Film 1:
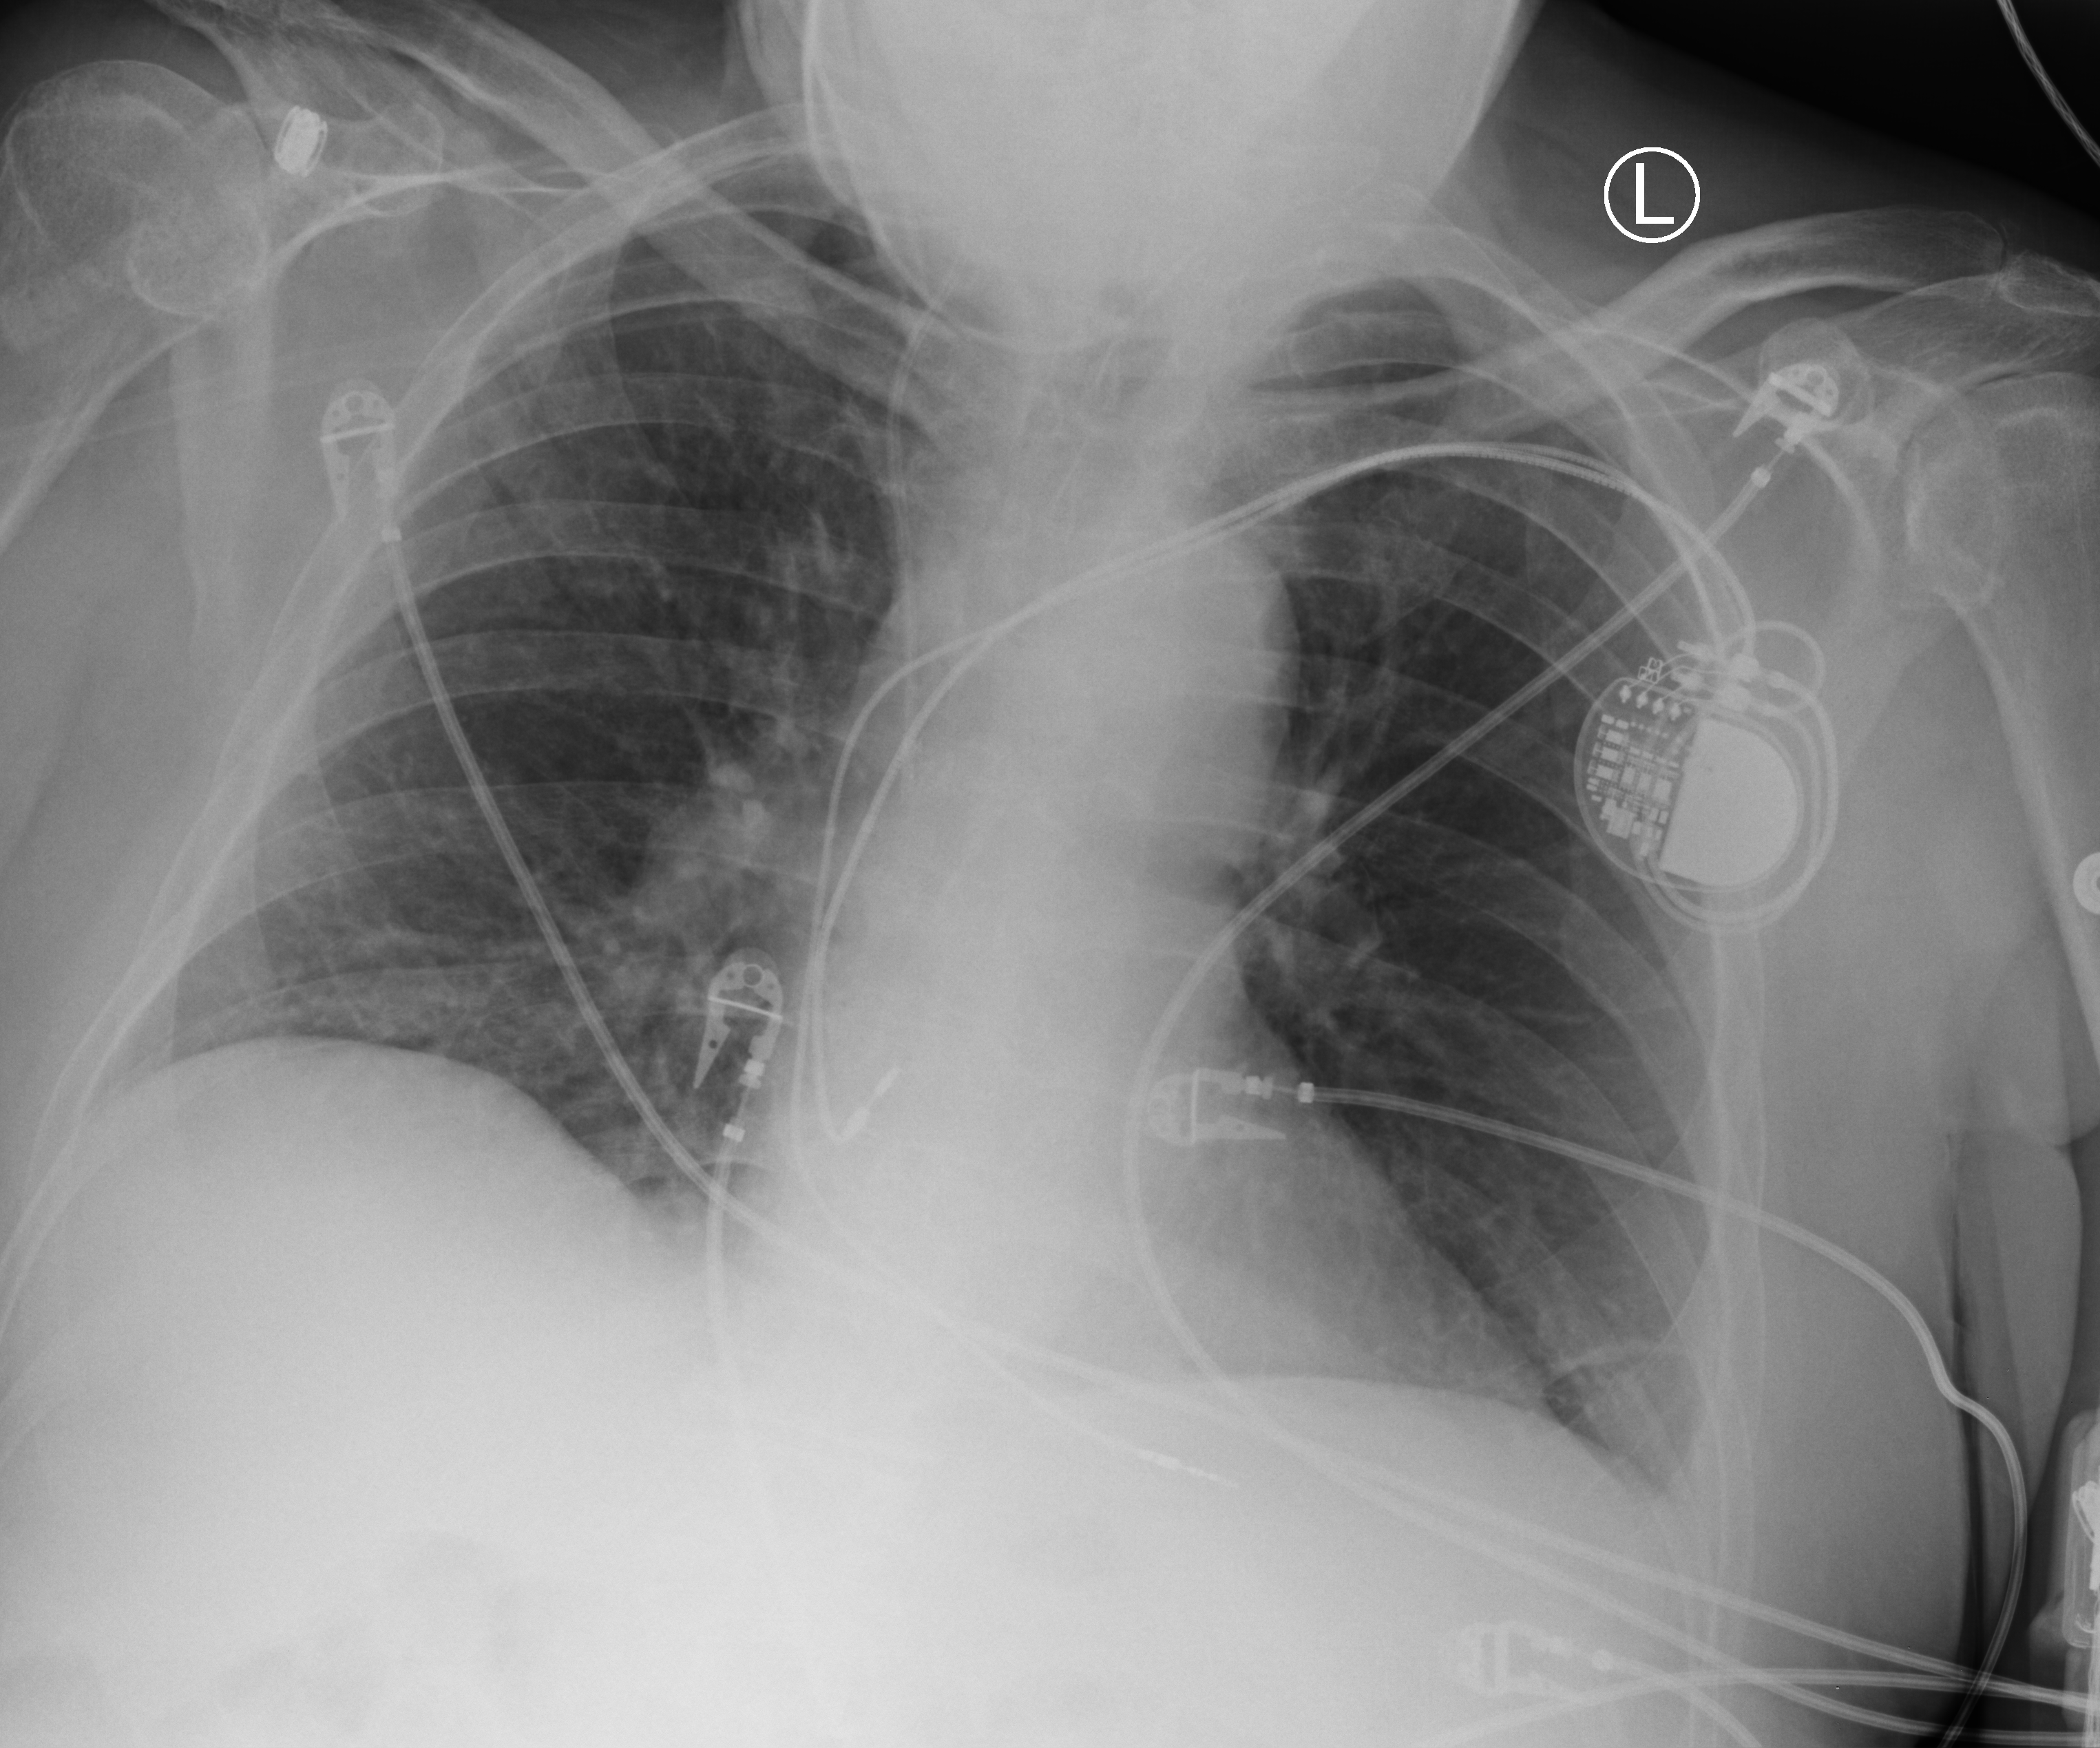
Frontal chest radiograph.
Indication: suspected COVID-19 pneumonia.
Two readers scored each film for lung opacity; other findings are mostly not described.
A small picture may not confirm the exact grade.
Right lung: ground-glass opacity, involving under 25%. Left lung: clear.
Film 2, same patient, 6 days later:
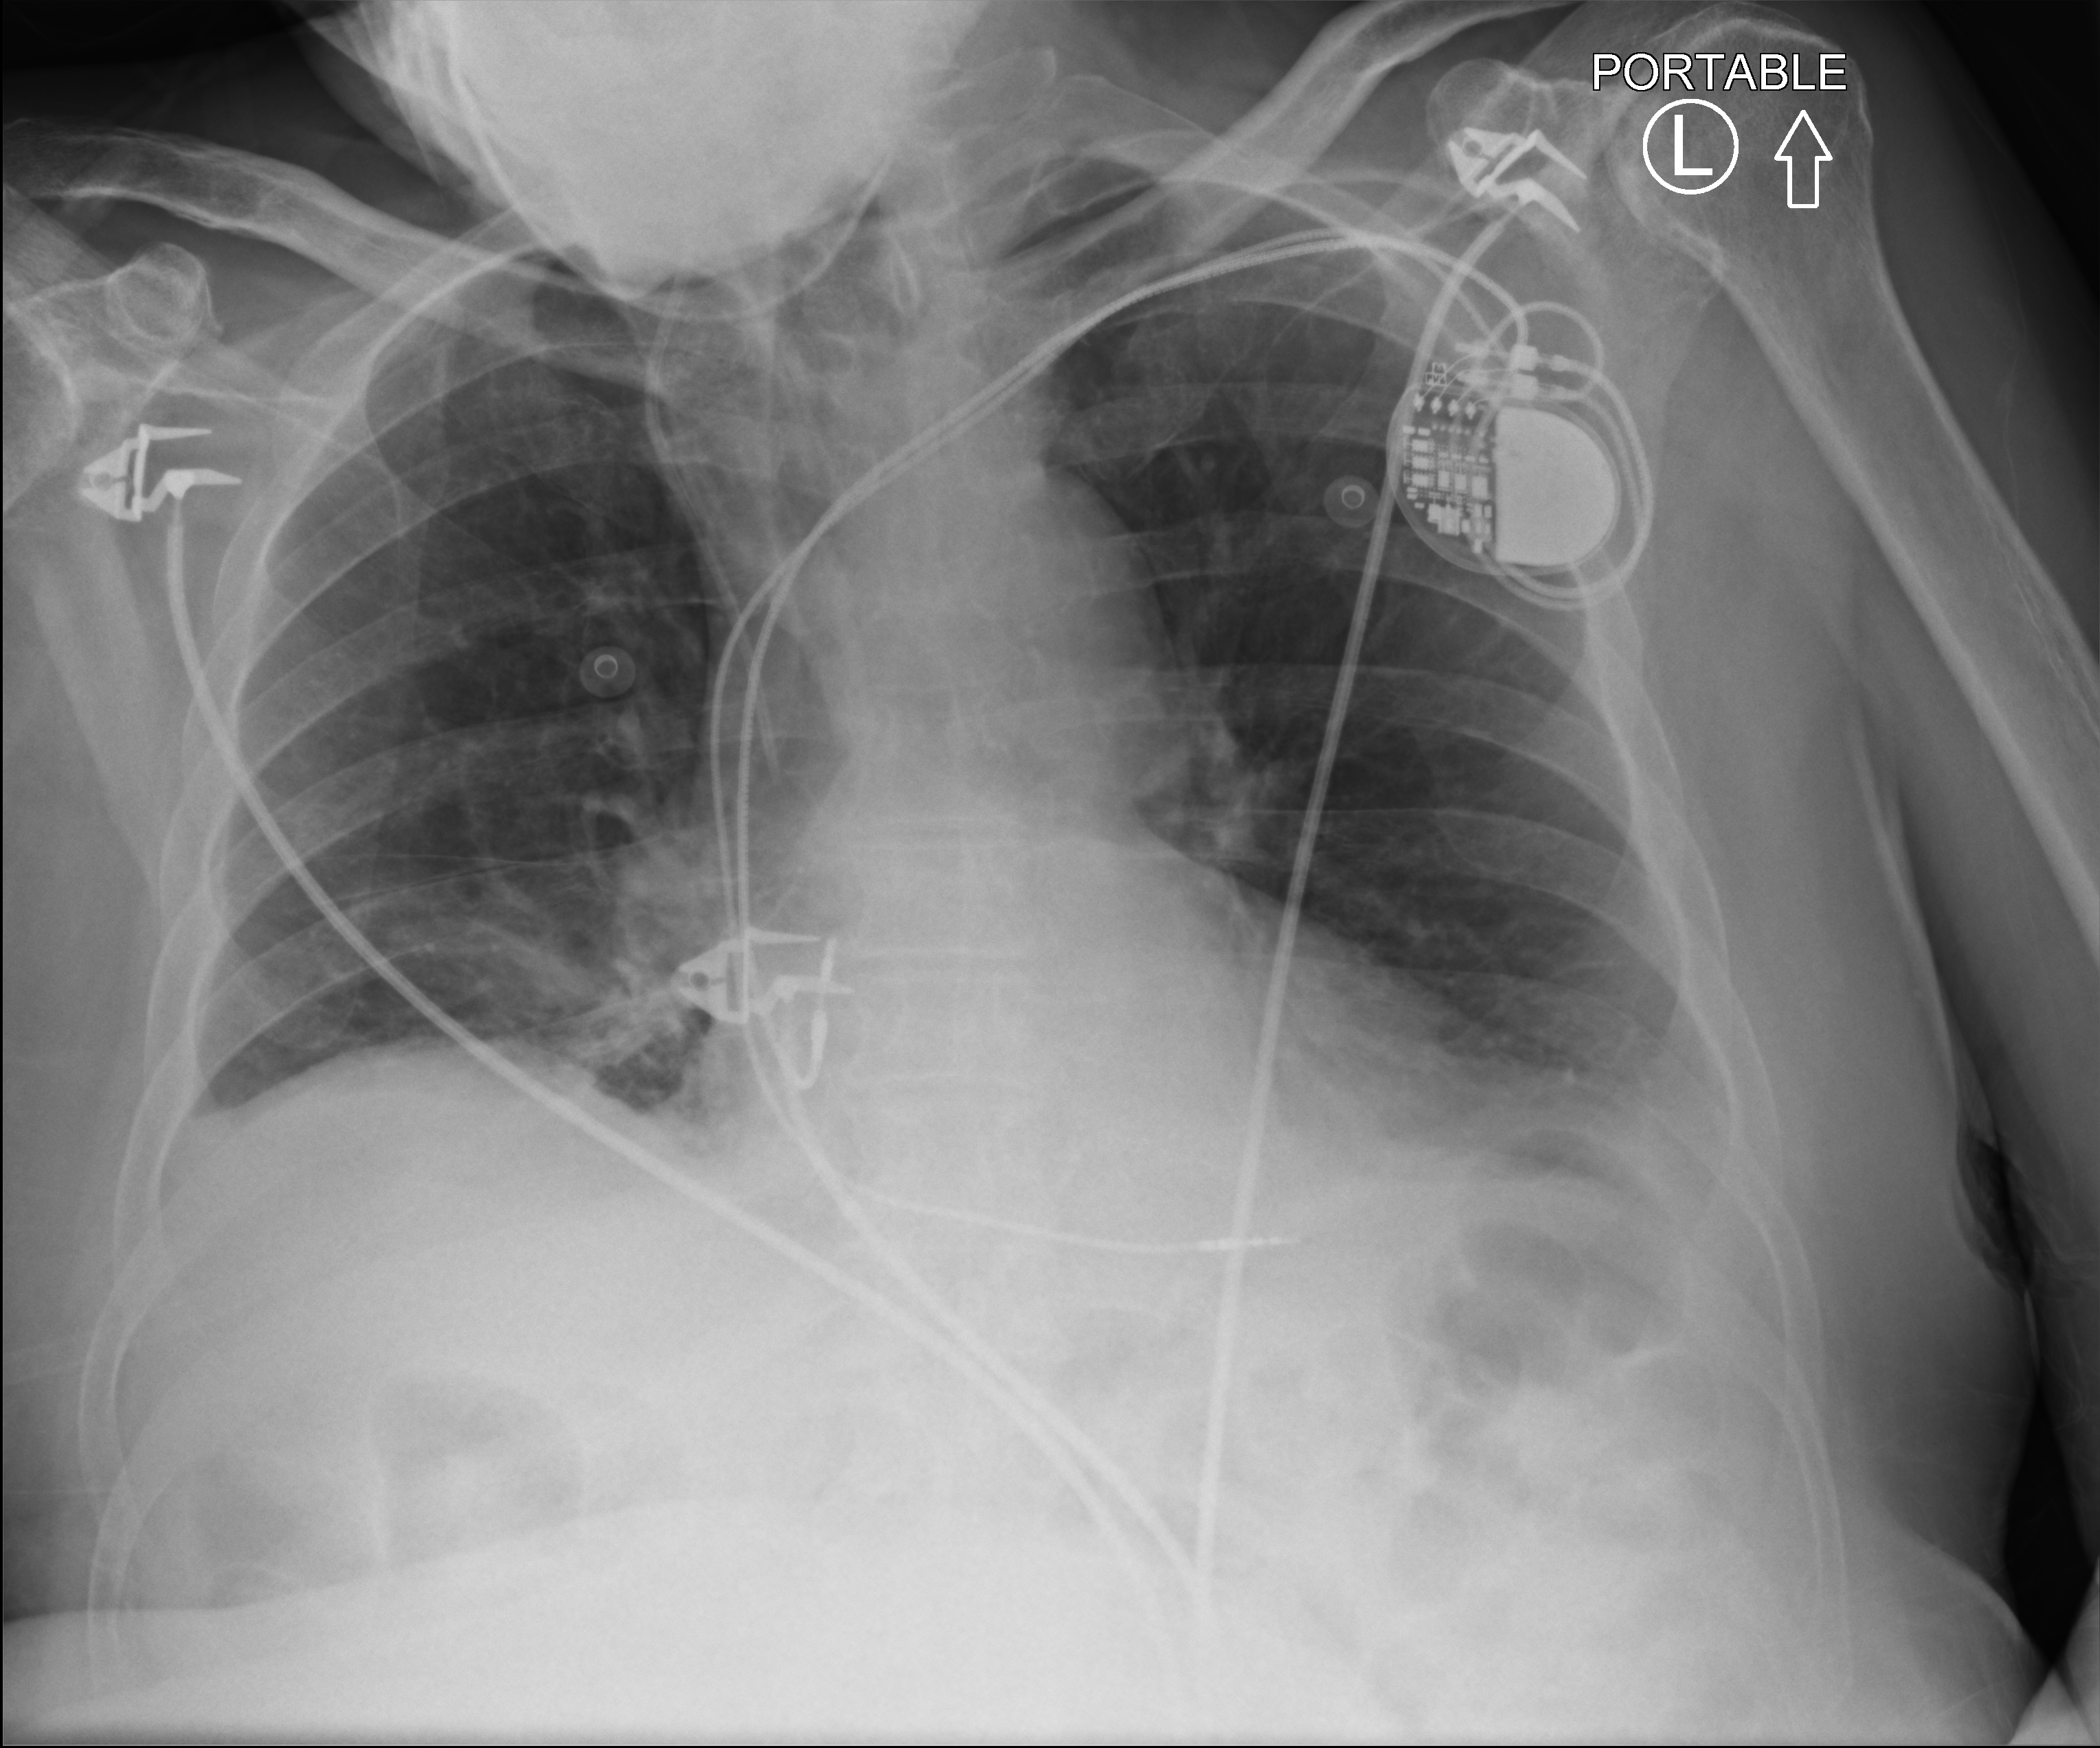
Right lung: one reader saw ground-glass opacity, involving under 25%; the other saw mixed opacity, mostly ground-glass, involving 25–50%. Left lung: one reader saw ground-glass opacity, involving under 25%; the other saw mixed opacity, mostly ground-glass, involving under 25%.
Note: possible bibasilar atelectasis.
From the first film to the last, mean total extent rose from 1 to 2.5 of 8.